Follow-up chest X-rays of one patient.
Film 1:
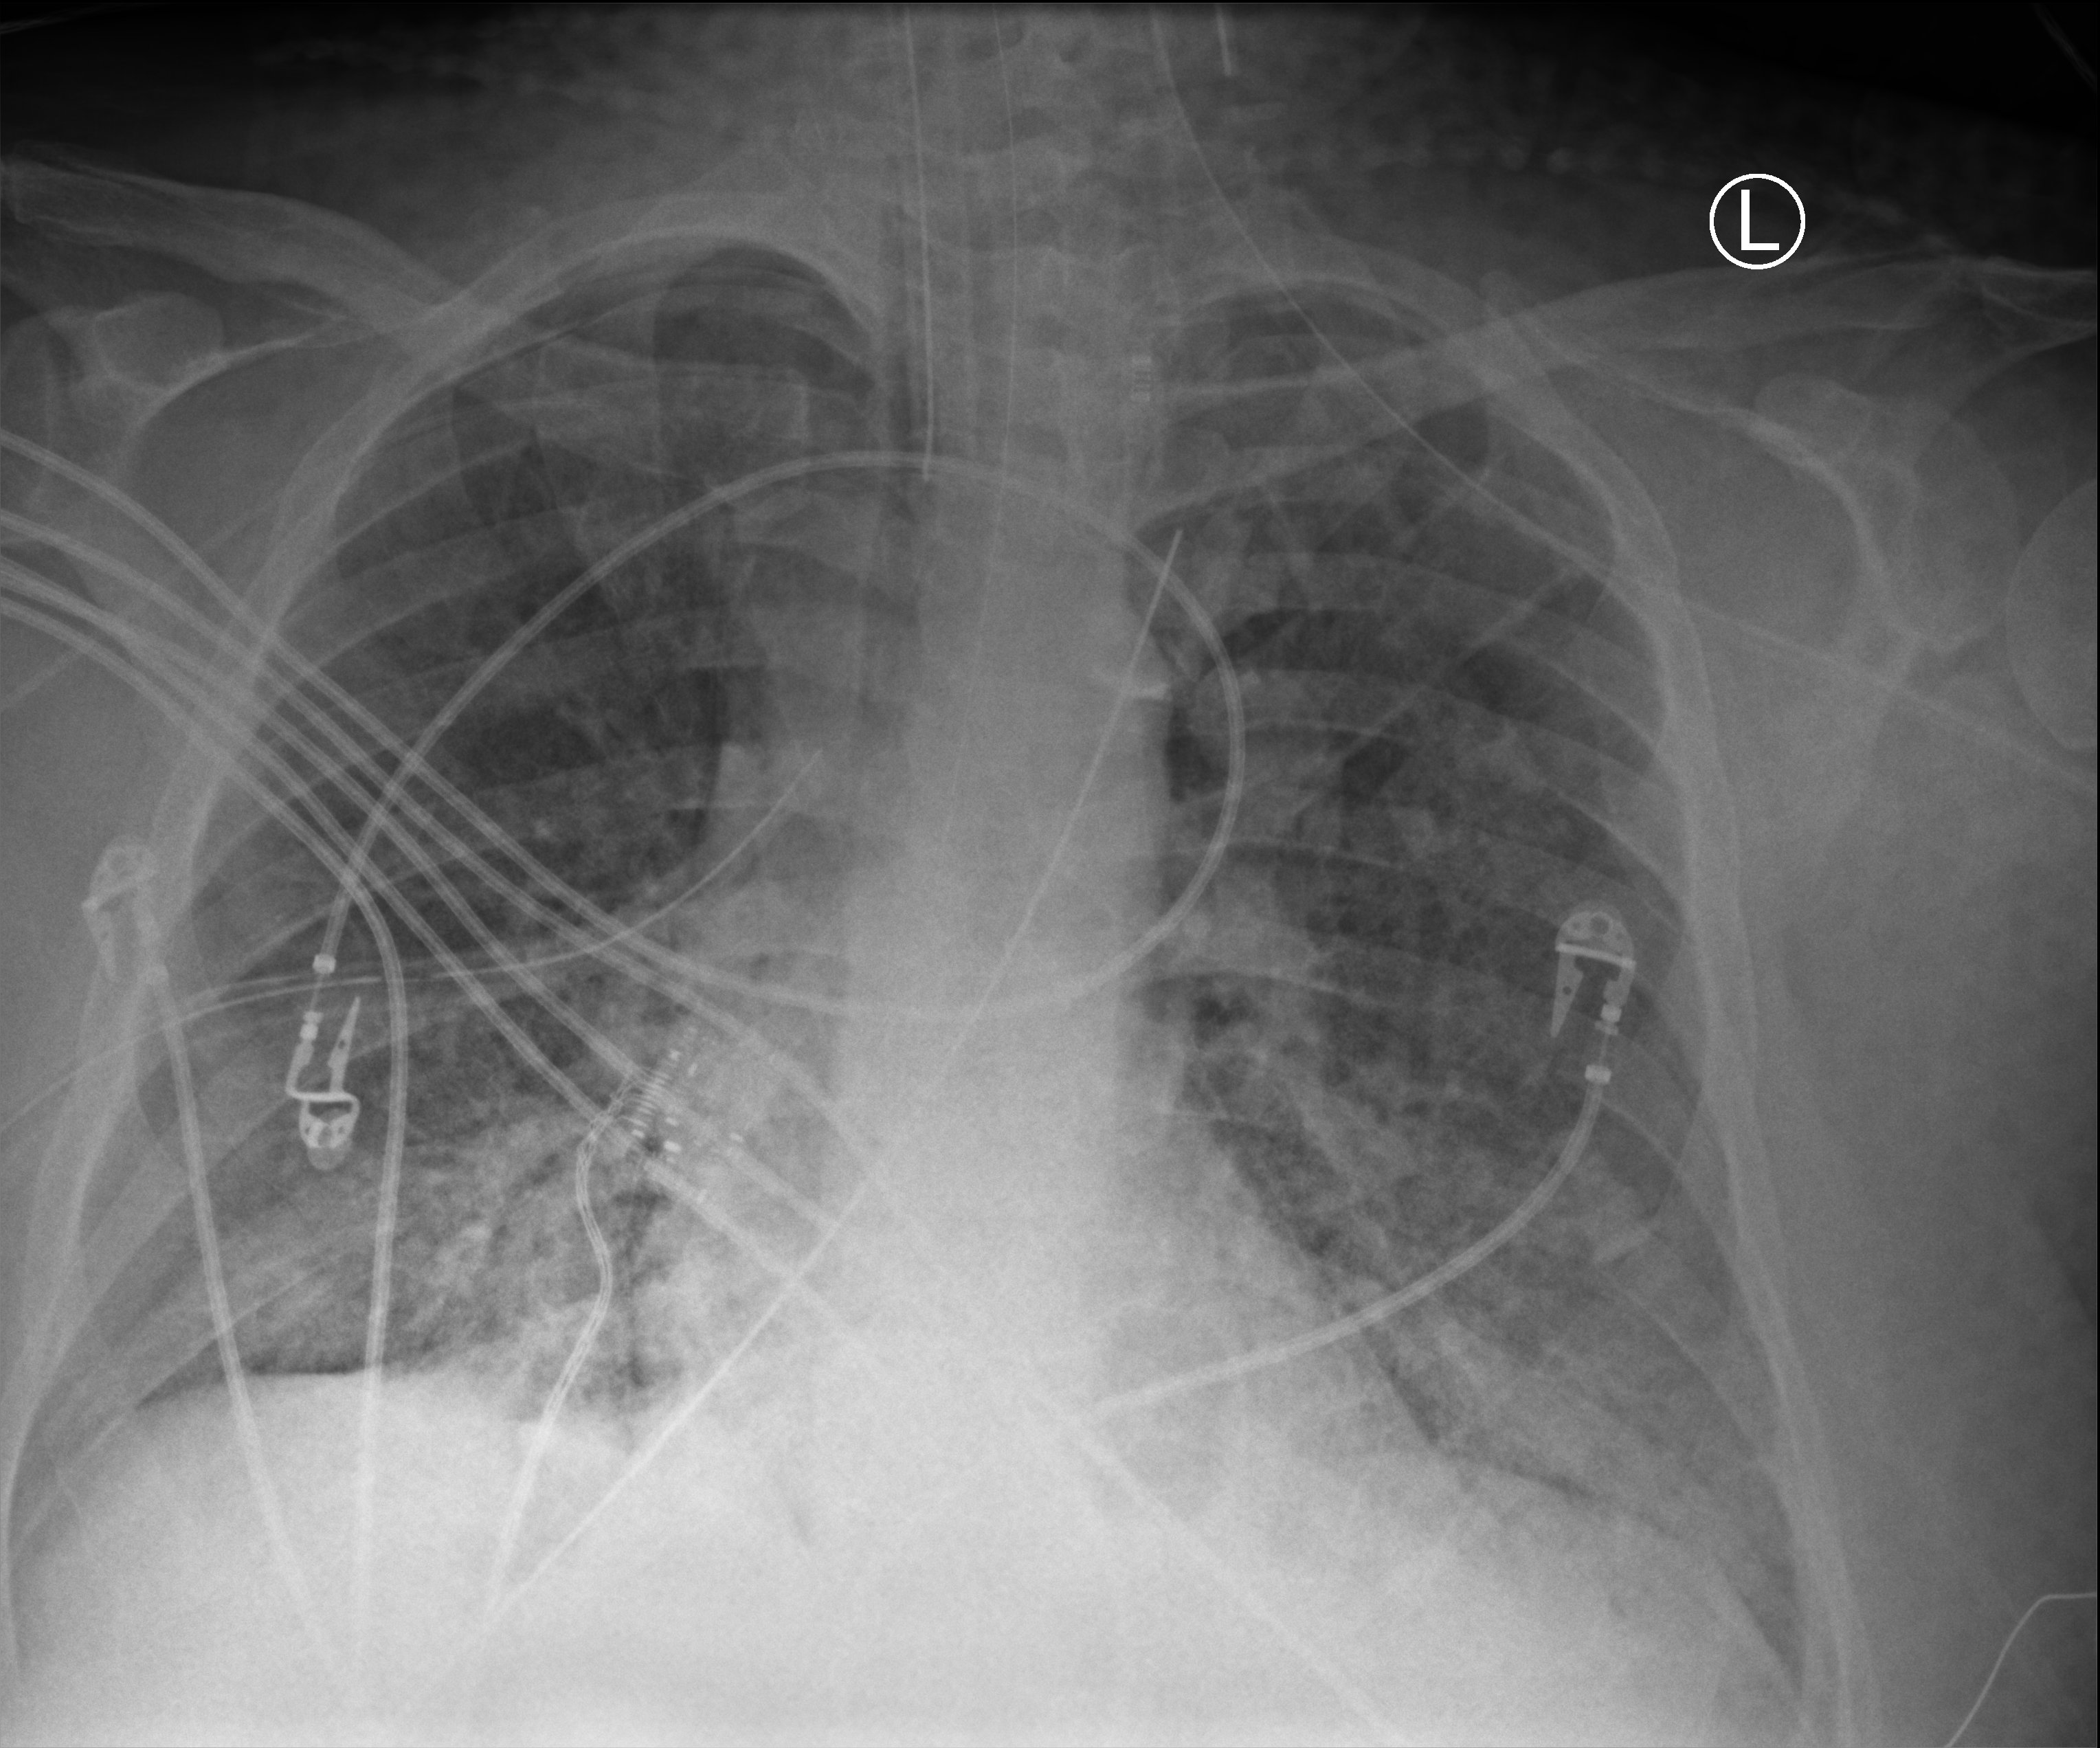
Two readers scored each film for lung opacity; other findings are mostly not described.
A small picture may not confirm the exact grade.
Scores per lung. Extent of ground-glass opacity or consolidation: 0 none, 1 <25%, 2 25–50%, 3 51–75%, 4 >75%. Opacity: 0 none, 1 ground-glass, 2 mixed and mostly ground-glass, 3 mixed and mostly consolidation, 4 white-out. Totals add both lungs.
{"reads": [{"right_extent": 4, "right_opacity": 2, "left_extent": 4, "left_opacity": 2}, {"right_extent": 3, "right_opacity": 2, "left_extent": 3, "left_opacity": 2}]}
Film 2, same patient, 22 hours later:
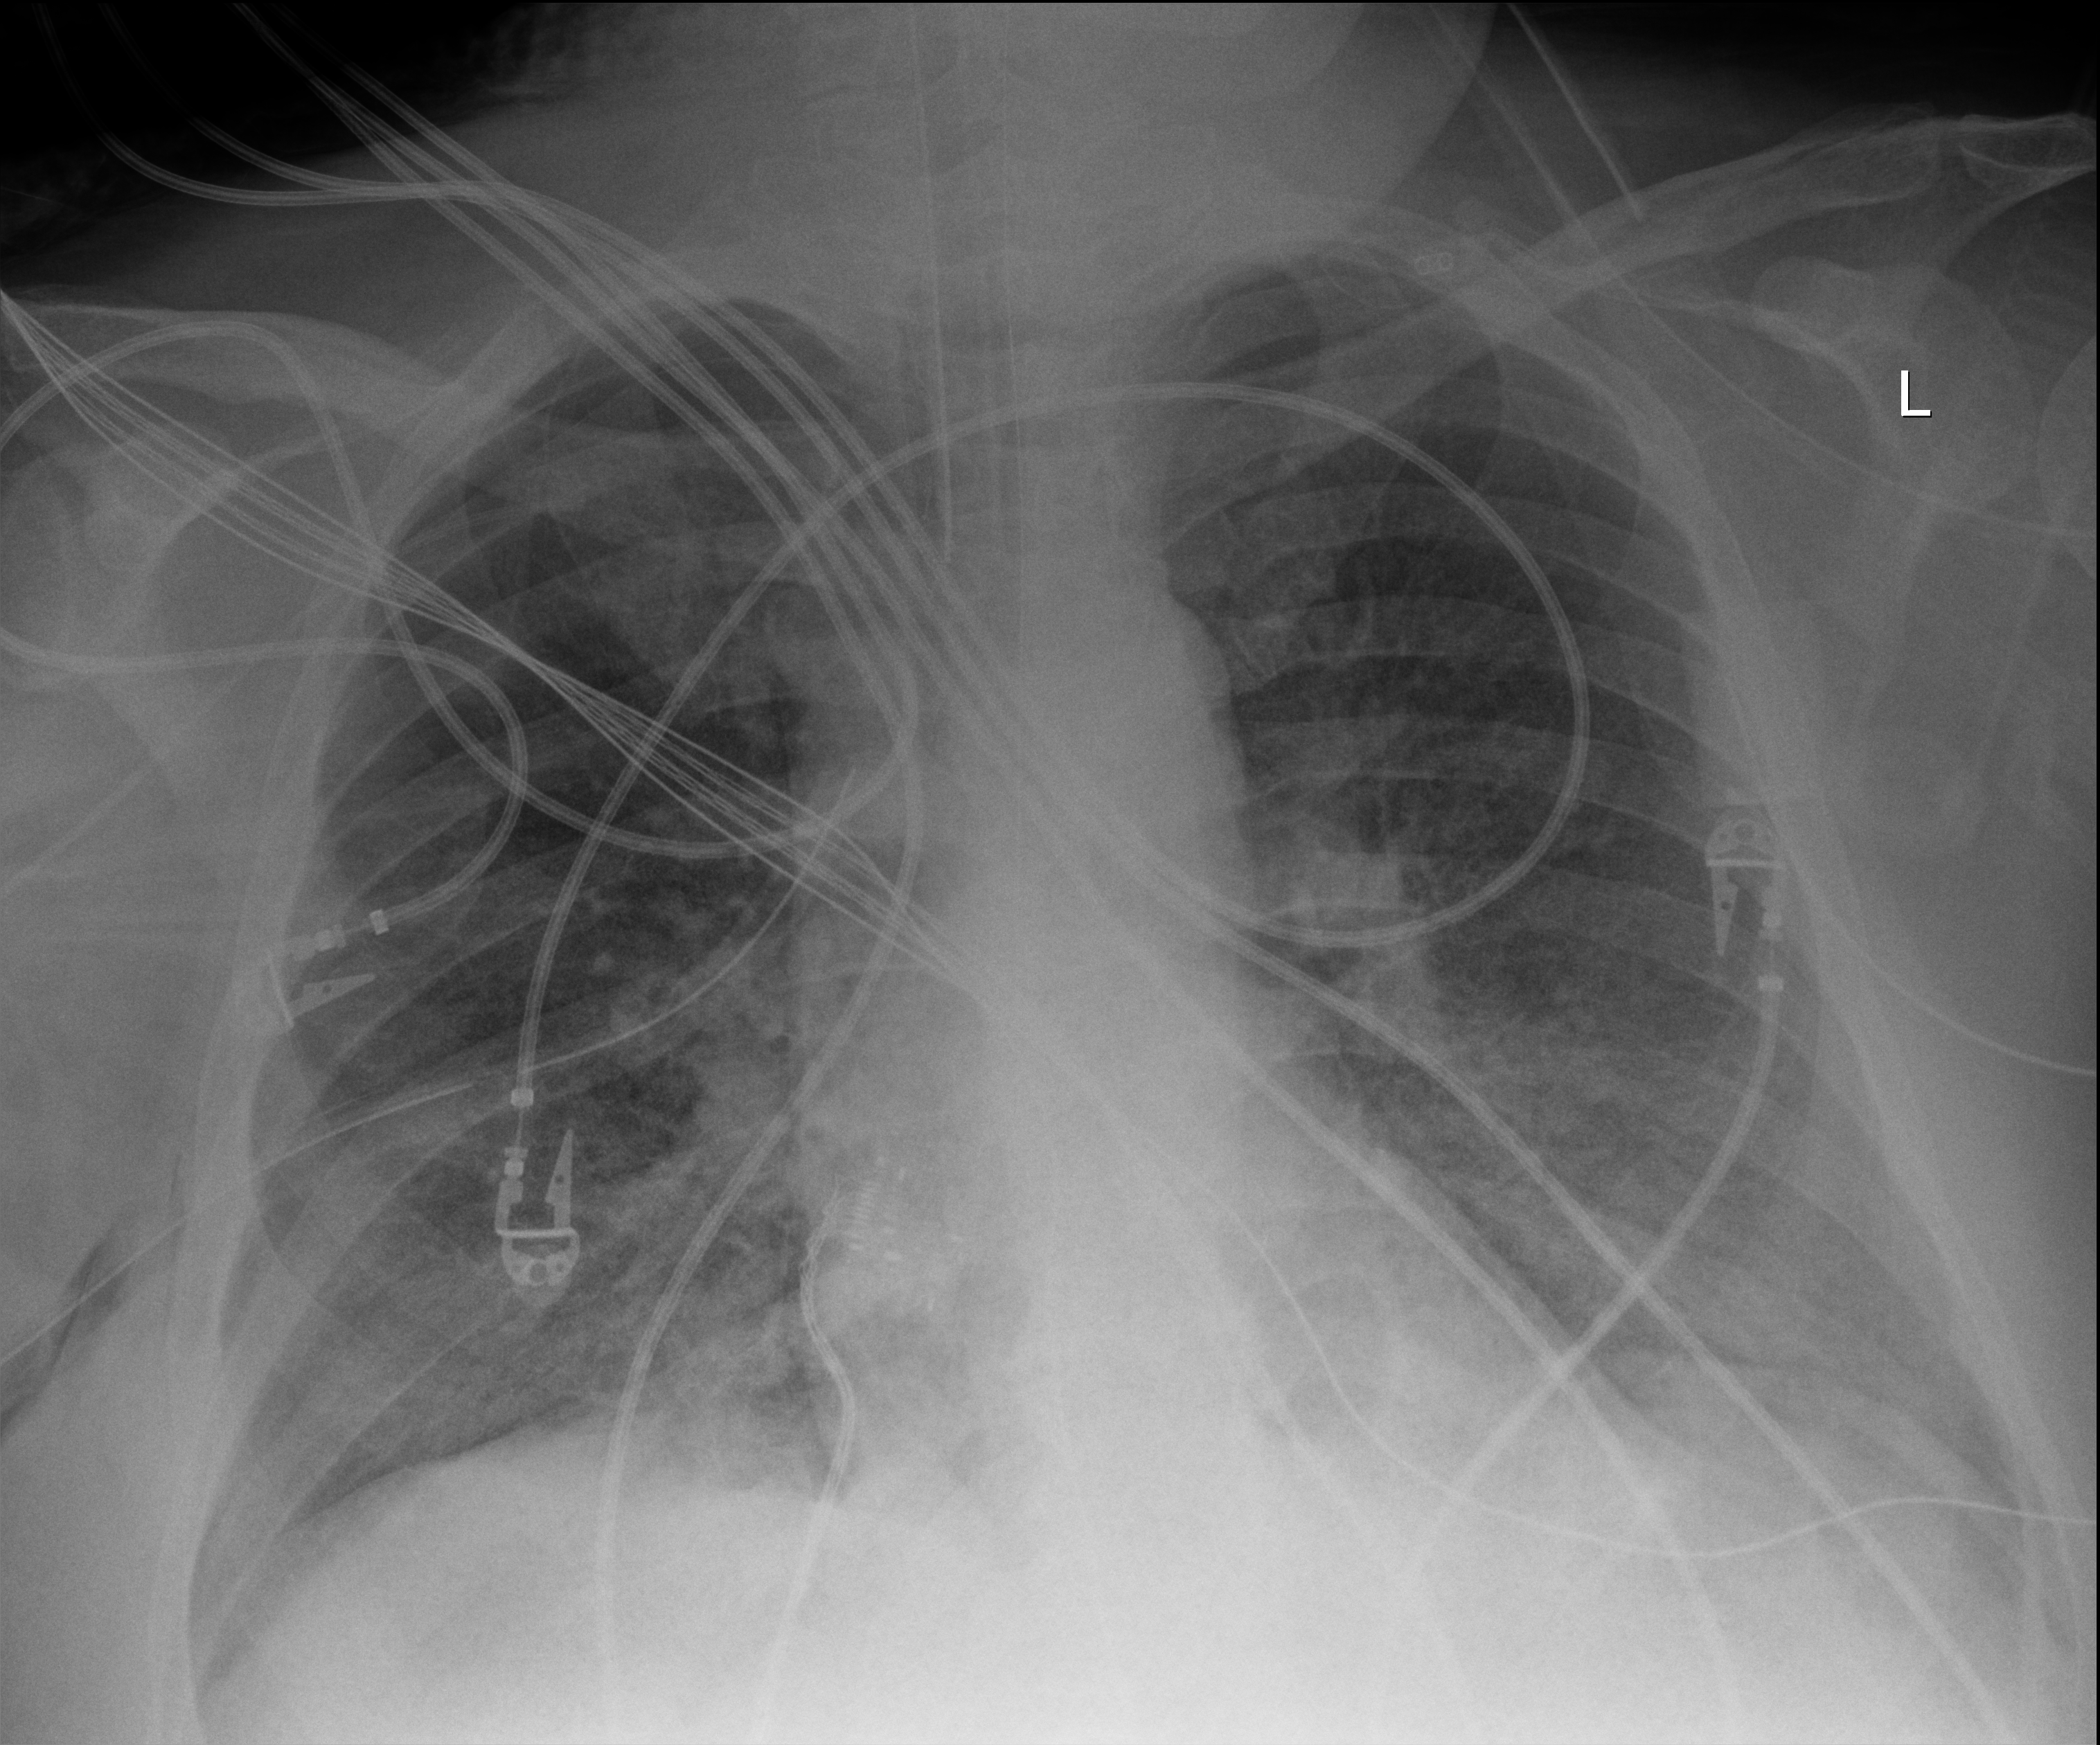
{"reads": [{"right_extent": 3, "right_opacity": 2, "left_extent": 4, "left_opacity": 2}, {"right_extent": 3, "right_opacity": 2, "left_extent": 3, "left_opacity": 2}]}
From the first film to the last, mean total extent fell from 7 to 6.5 of 8.